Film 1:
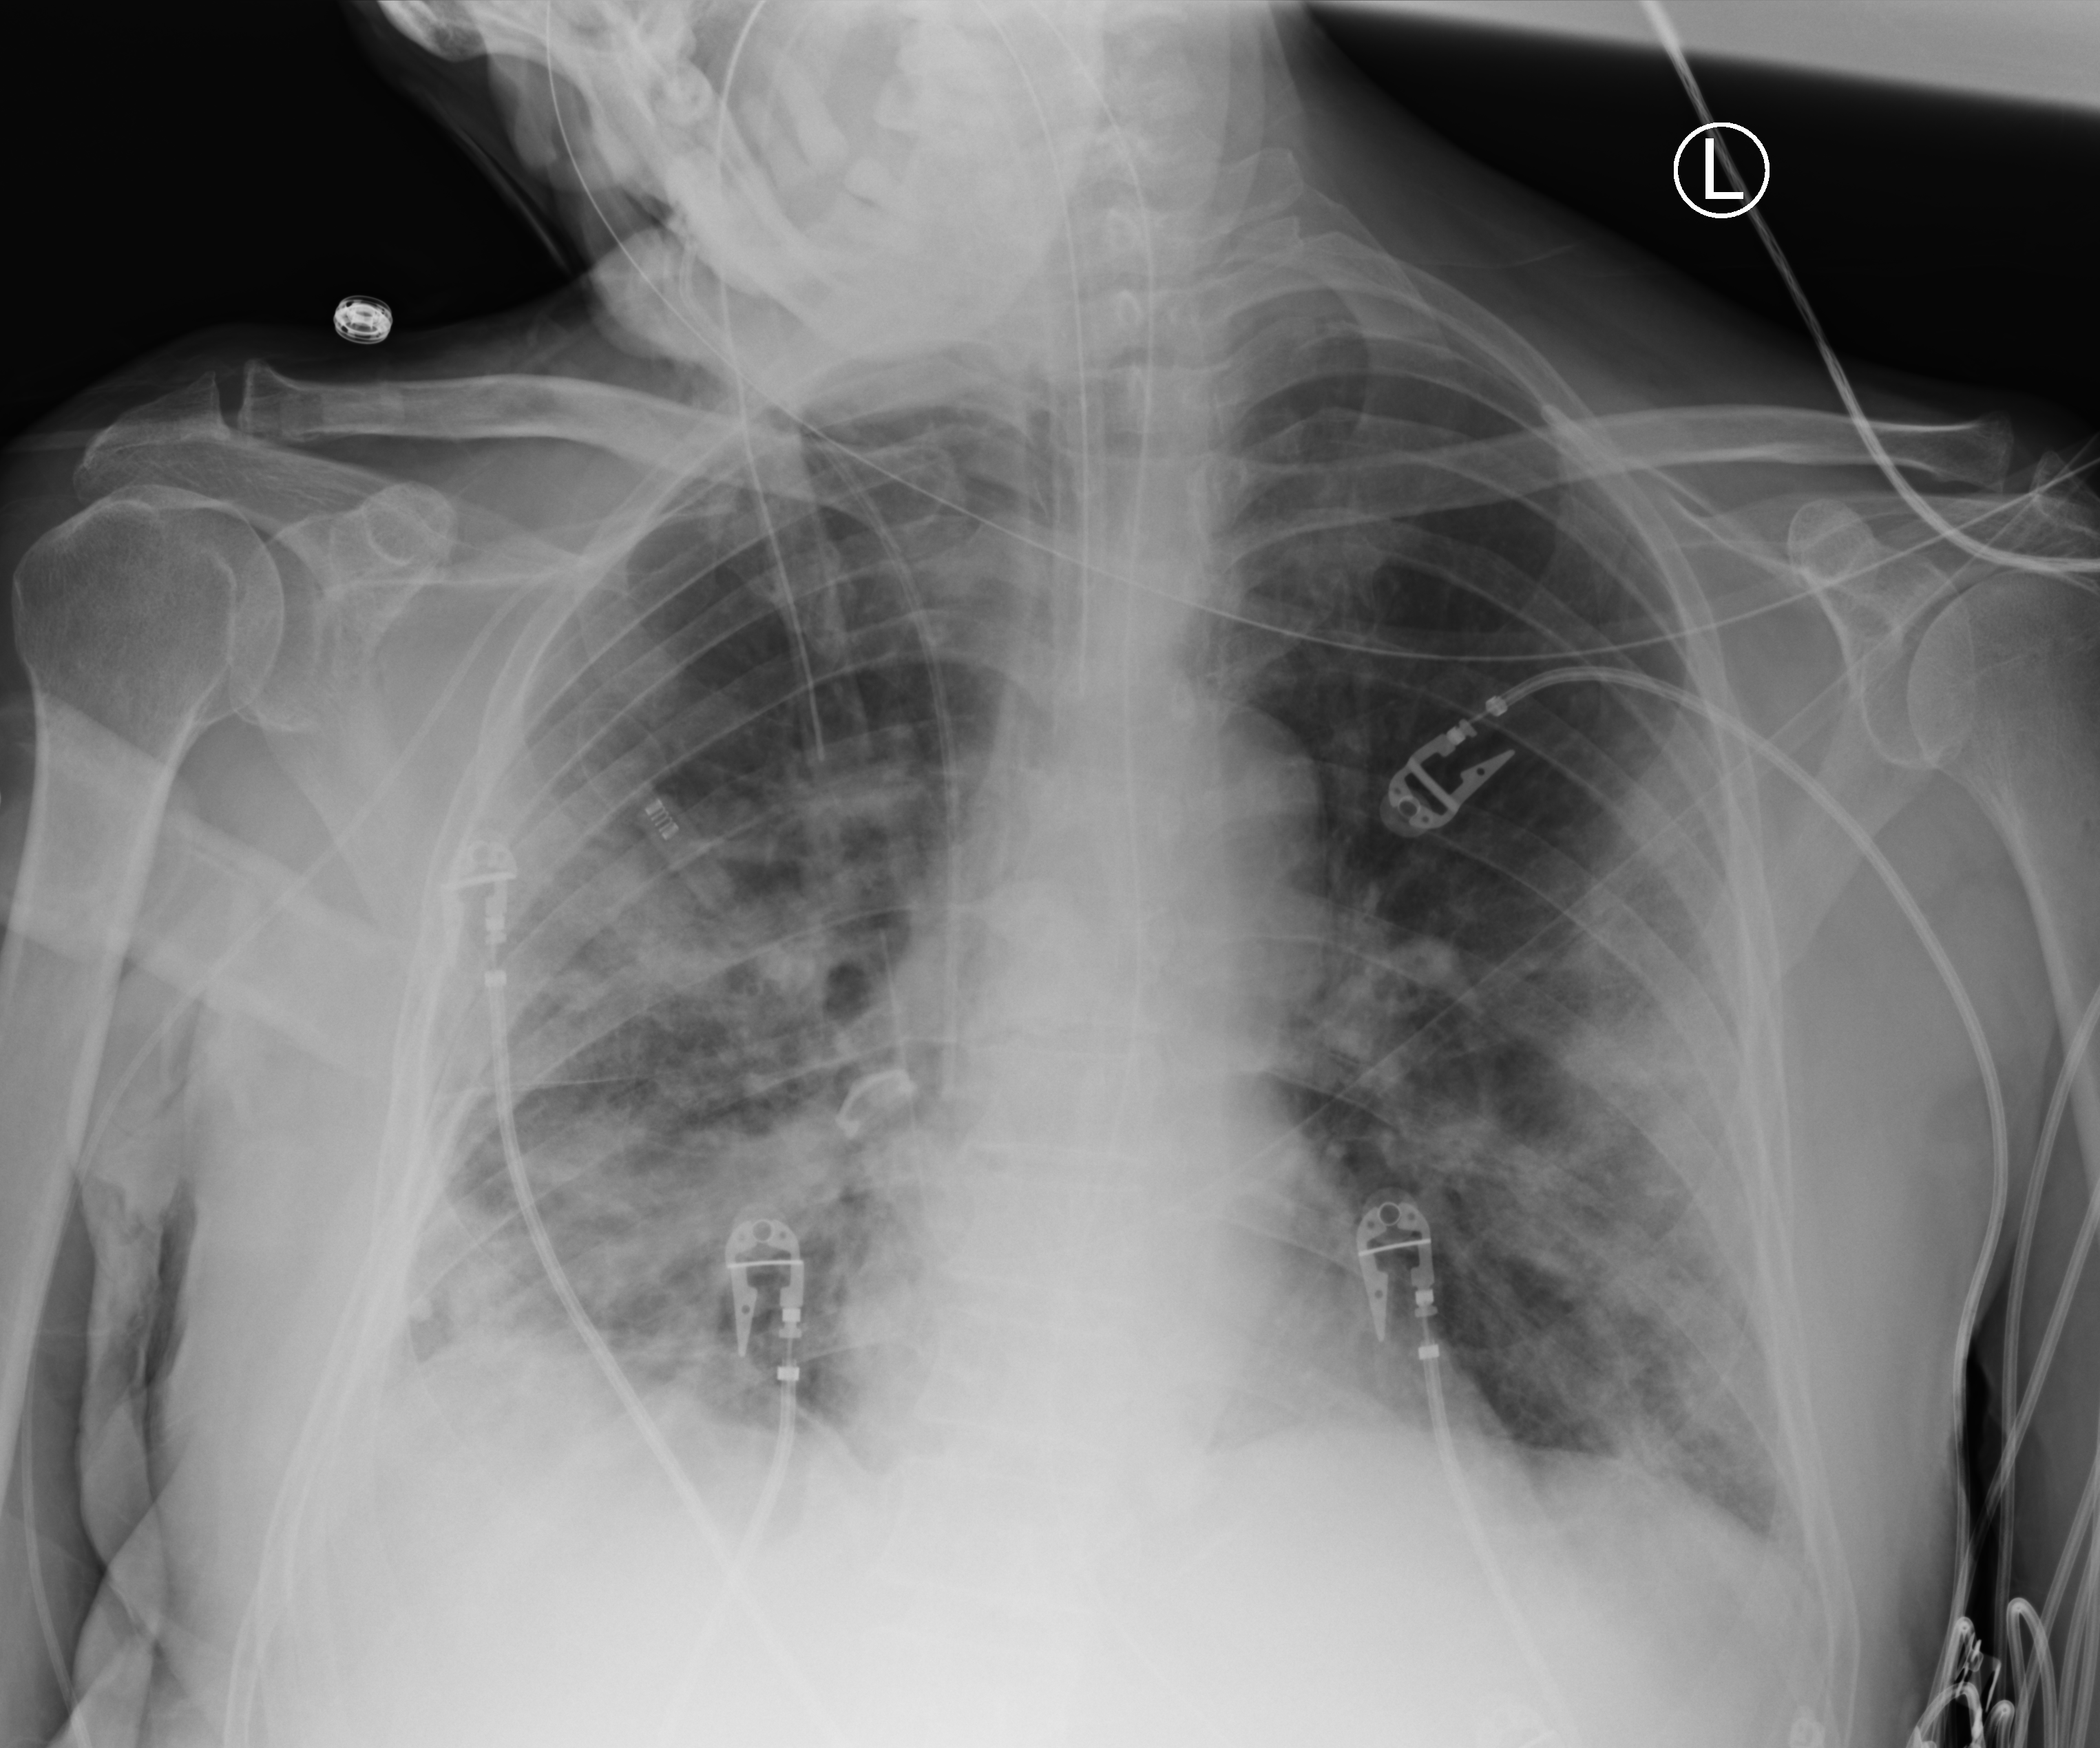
Chest X-ray, frontal view.
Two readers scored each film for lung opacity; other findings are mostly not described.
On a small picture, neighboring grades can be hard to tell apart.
Right lung: mixed opacity, mostly consolidation, involving 51–100% (readers differ). Left lung: mixed opacity, mostly ground-glass, involving 51–75%.
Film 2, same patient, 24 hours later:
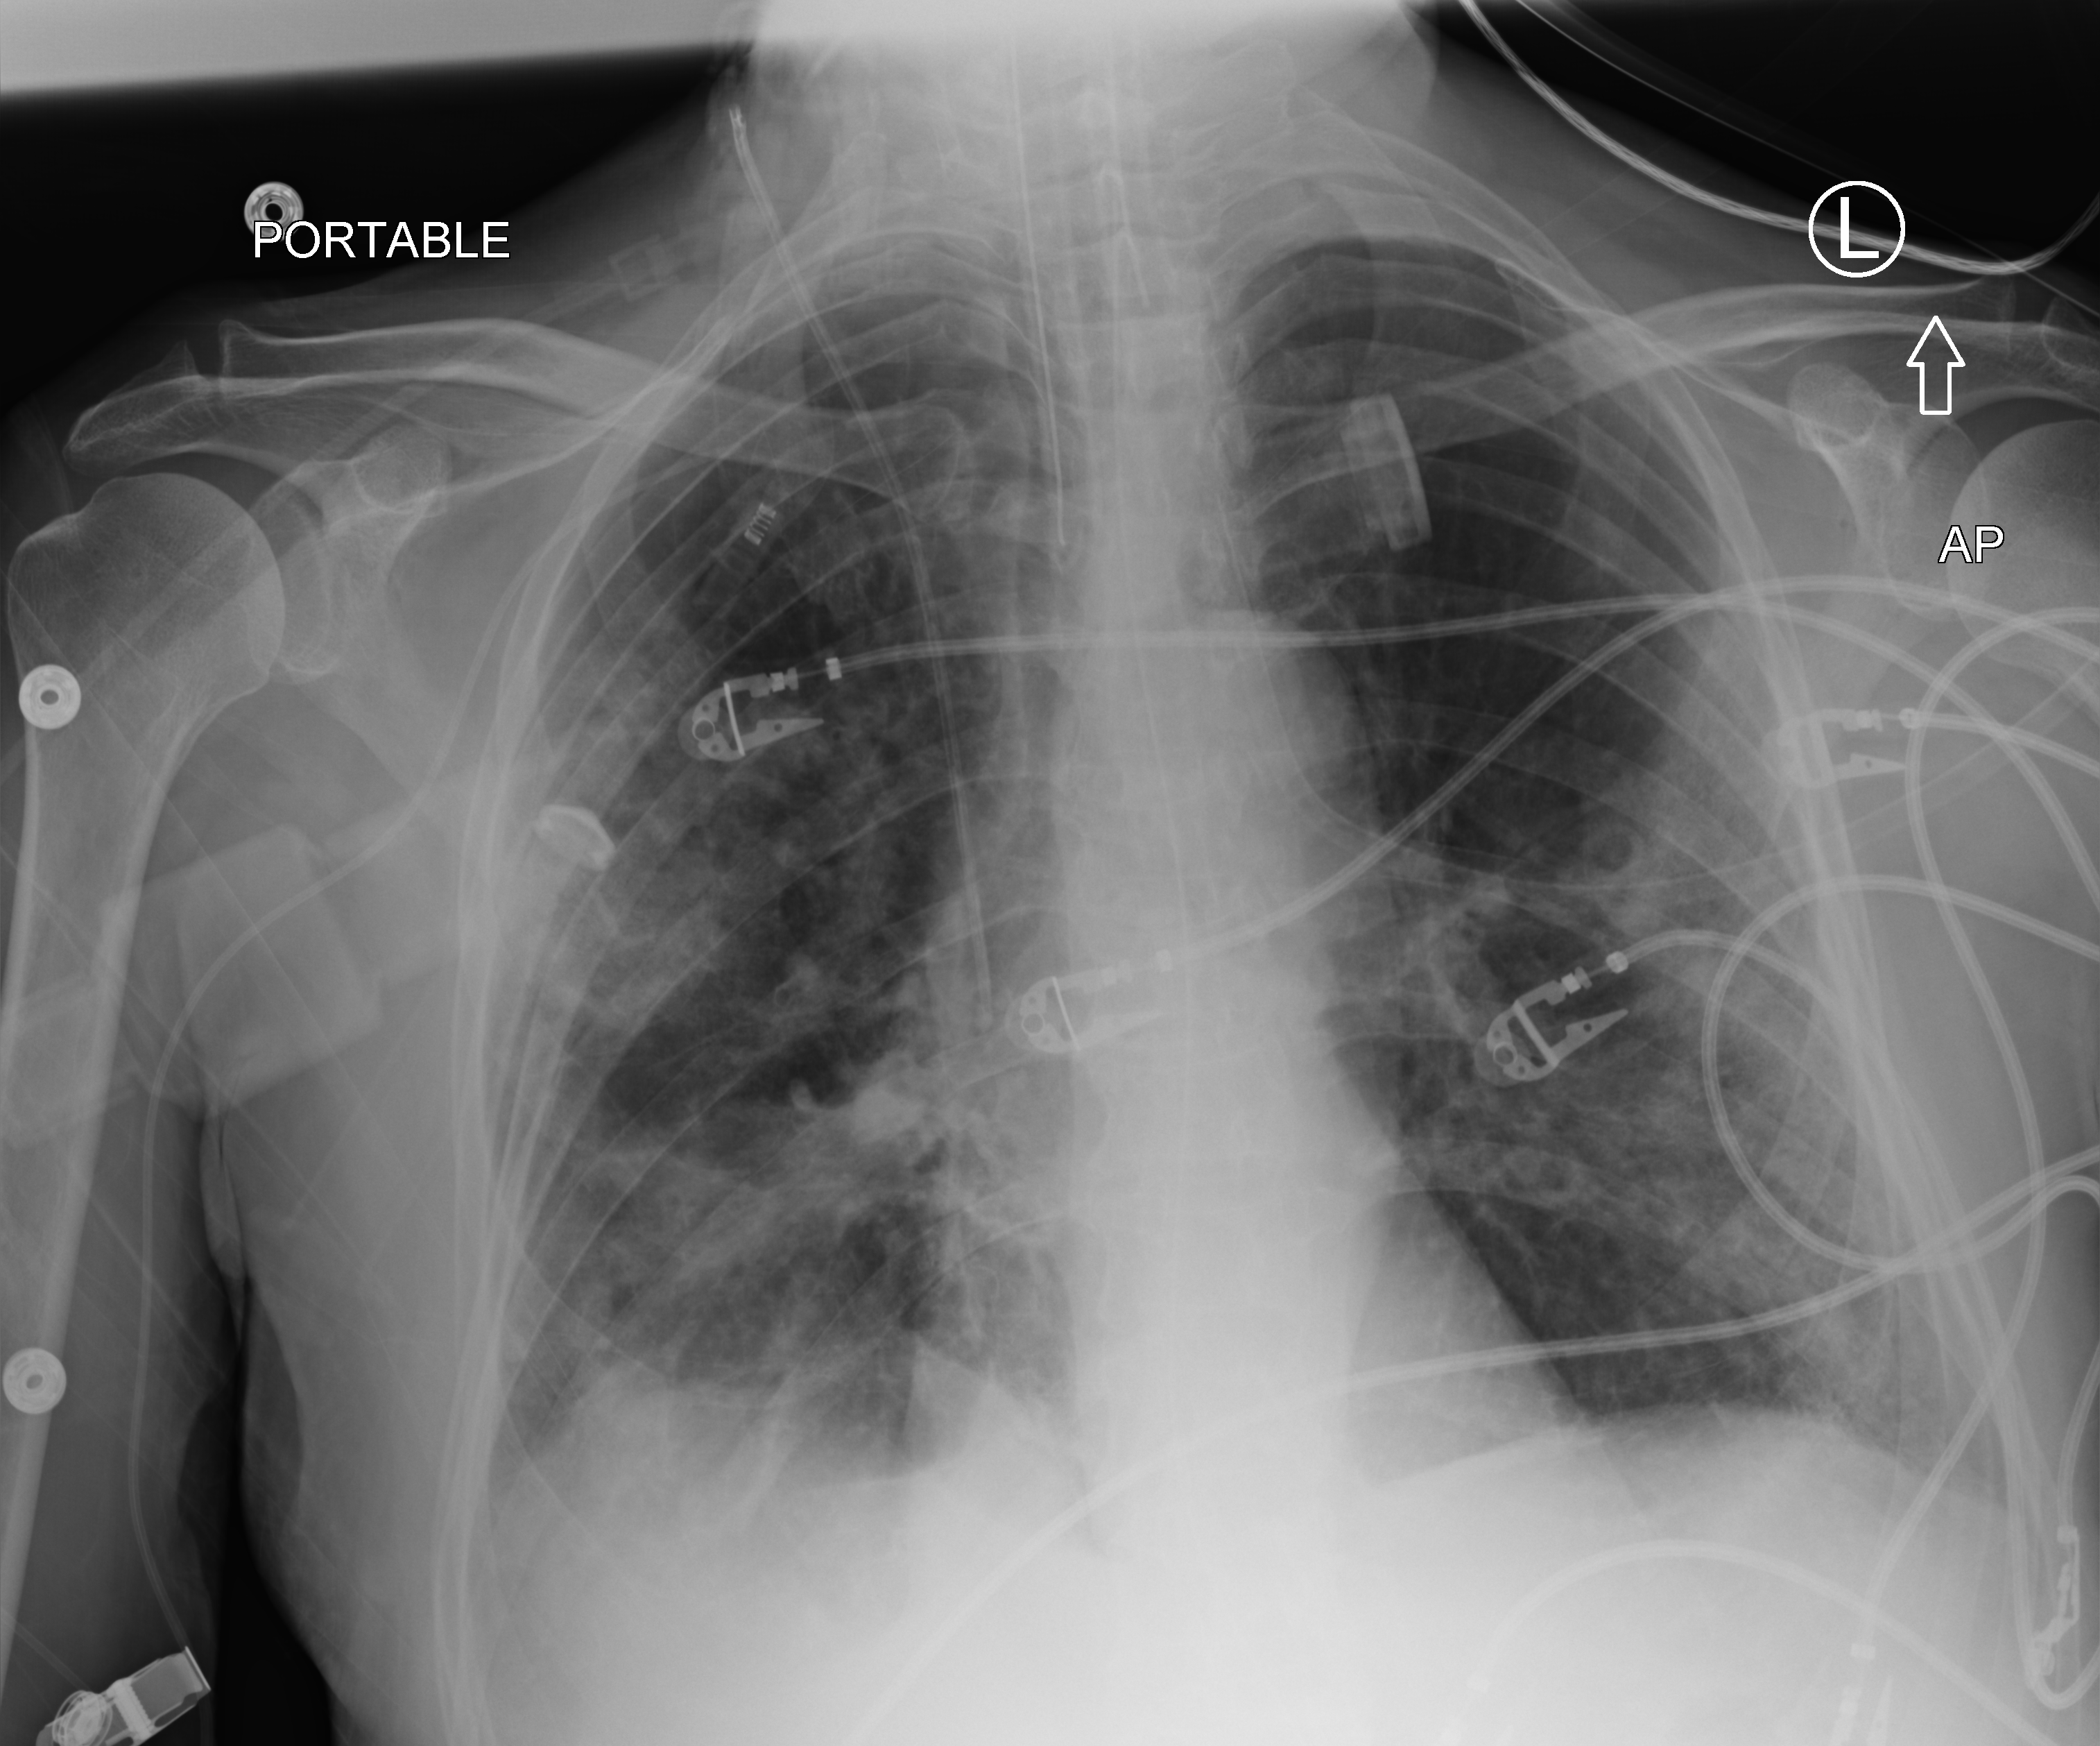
Right lung: mixed opacity, mostly ground-glass, involving 51–100% (readers differ). Left lung: mixed opacity, mostly ground-glass, involving 51–75%.
The first and last films have the same mean total extent, 6.5 of 8.